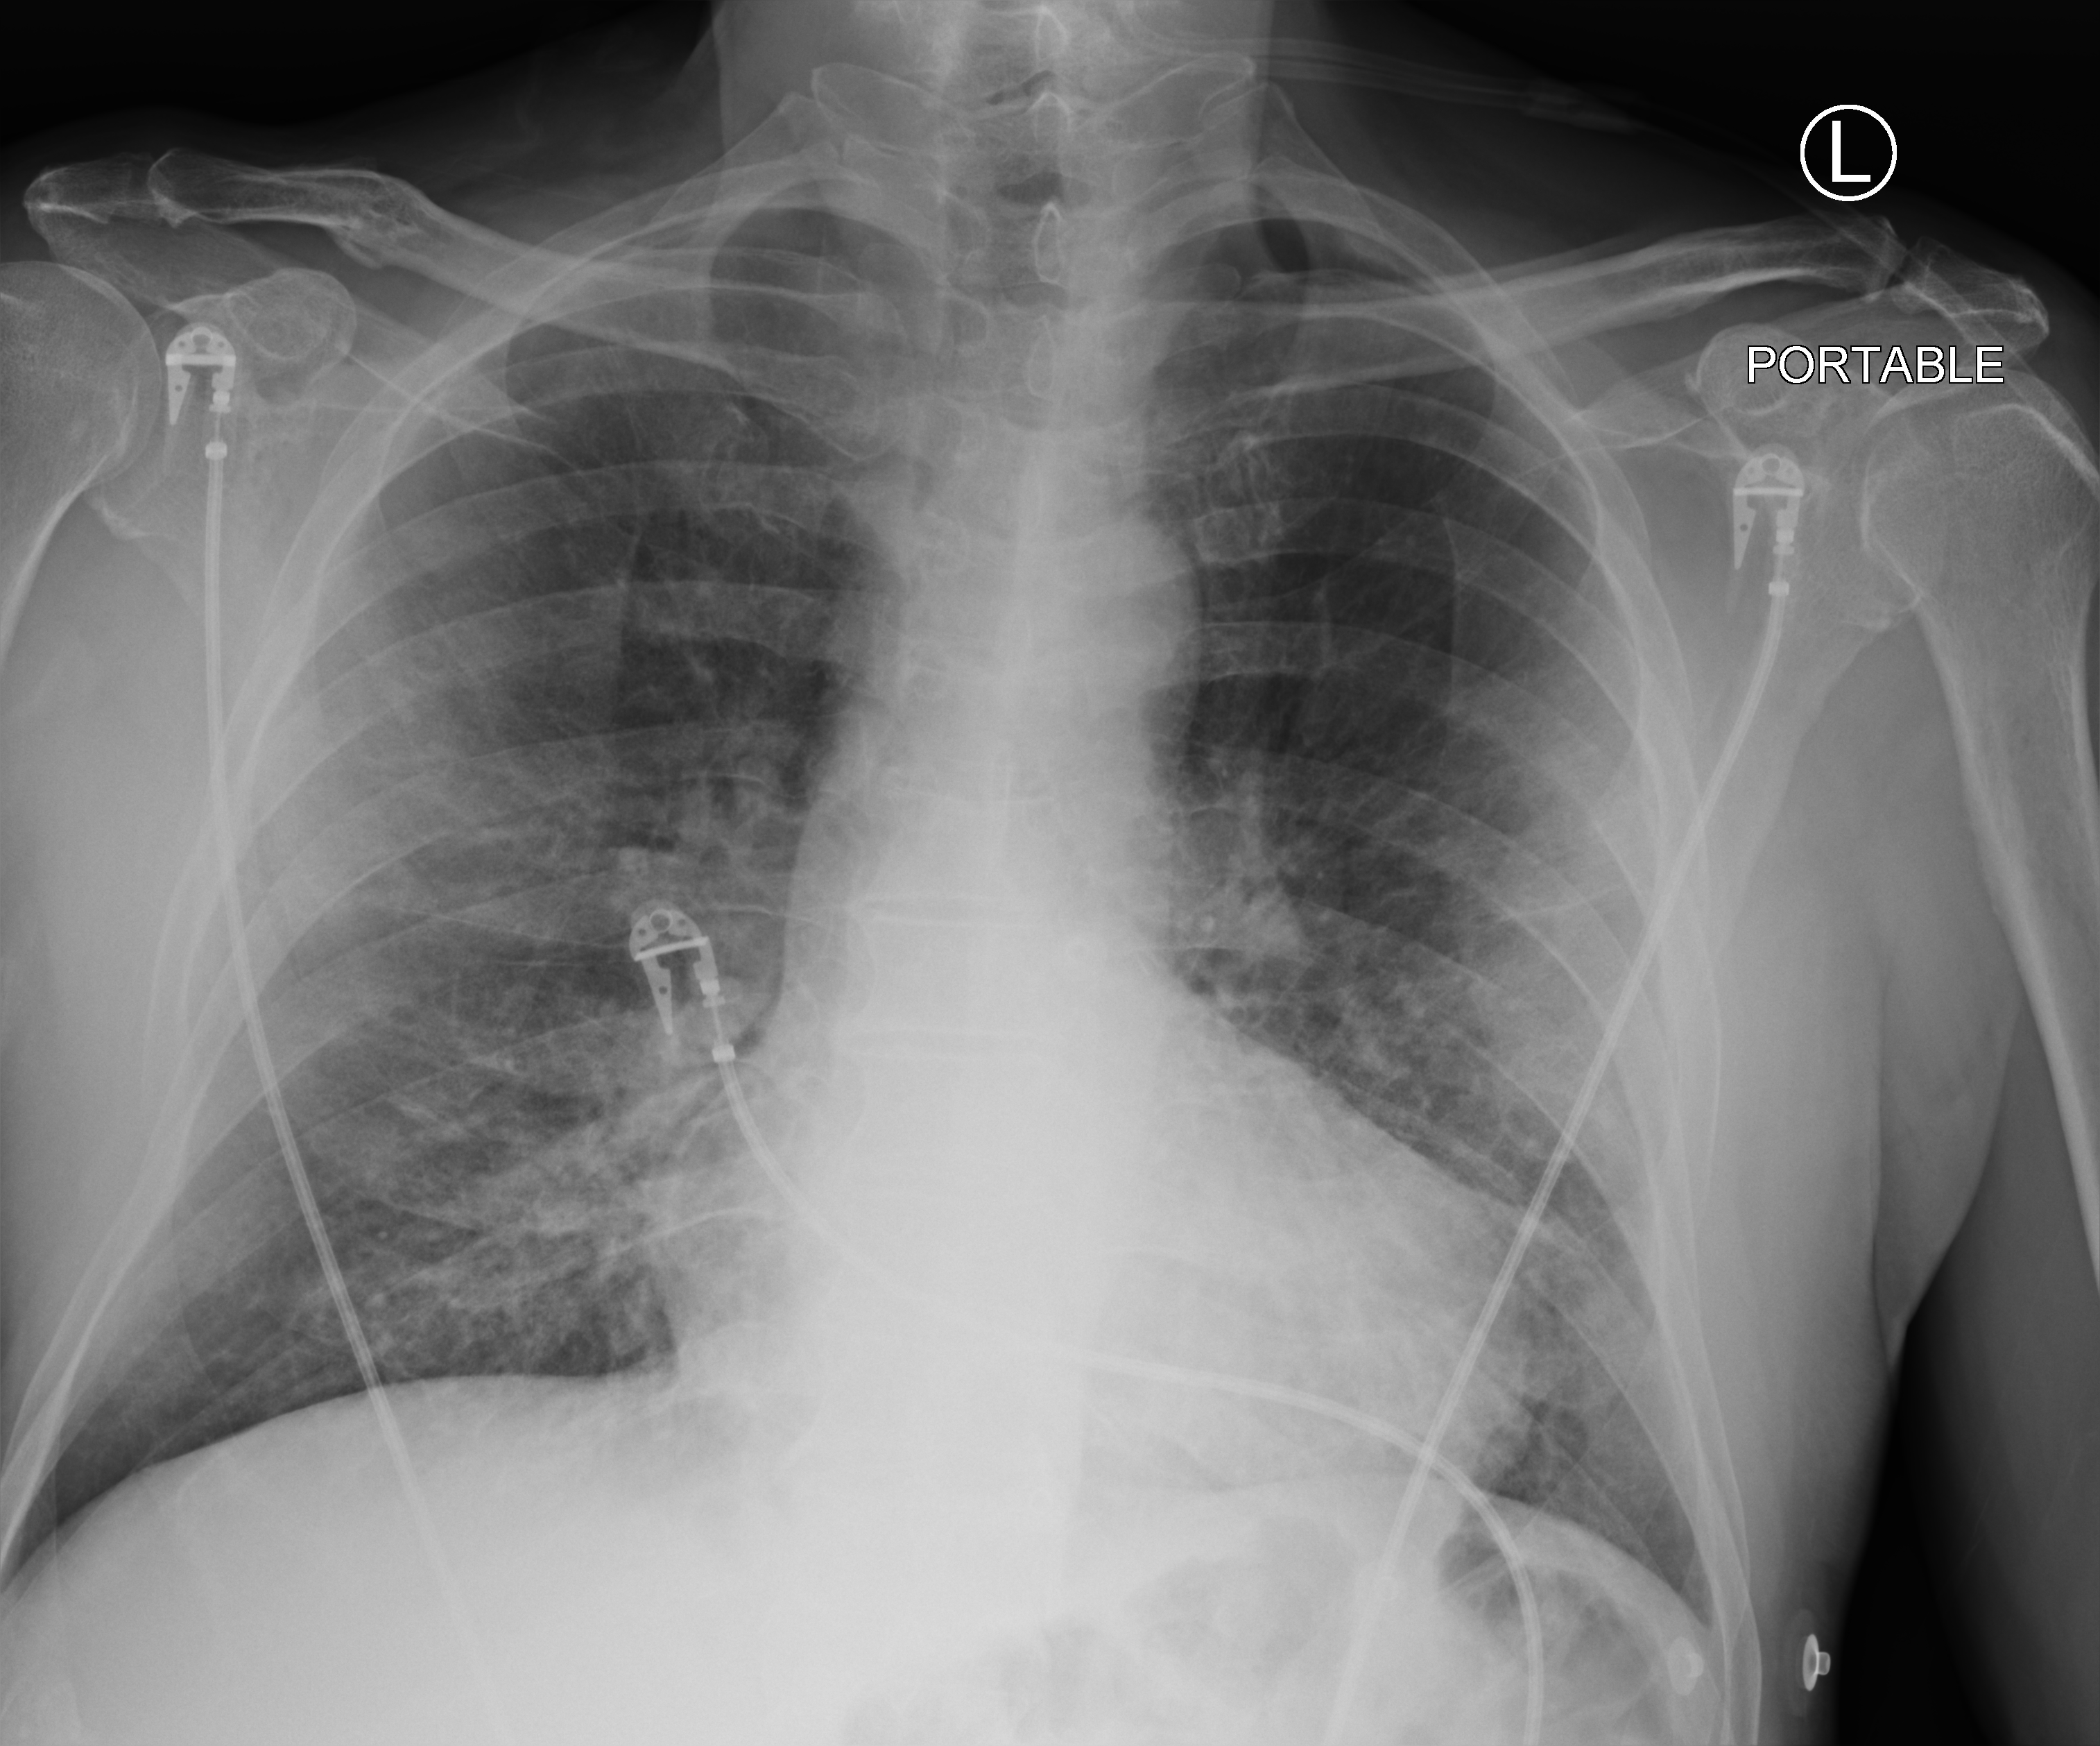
Frontal chest film.
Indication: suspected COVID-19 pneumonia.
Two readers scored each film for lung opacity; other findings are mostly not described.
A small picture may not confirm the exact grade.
Right lung: one reader saw mixed opacity, mostly ground-glass, involving 51–75%; the other saw ground-glass opacity, involving under 25%. Left lung: mixed opacity, mostly ground-glass, involving 51–75%.